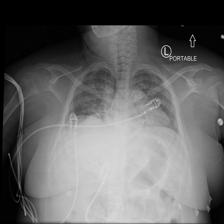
Chest X-ray, frontal view.
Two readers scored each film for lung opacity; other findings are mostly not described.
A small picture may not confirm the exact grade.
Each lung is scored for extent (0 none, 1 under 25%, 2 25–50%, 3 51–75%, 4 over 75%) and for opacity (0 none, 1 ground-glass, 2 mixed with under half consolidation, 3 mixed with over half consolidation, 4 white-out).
Reader 1: extent right 4, left 4 (total 8); opacity right 2, left 2 (total 4).
Reader 2: extent right 4, left 4 (total 8); opacity right 2, left 2 (total 4).